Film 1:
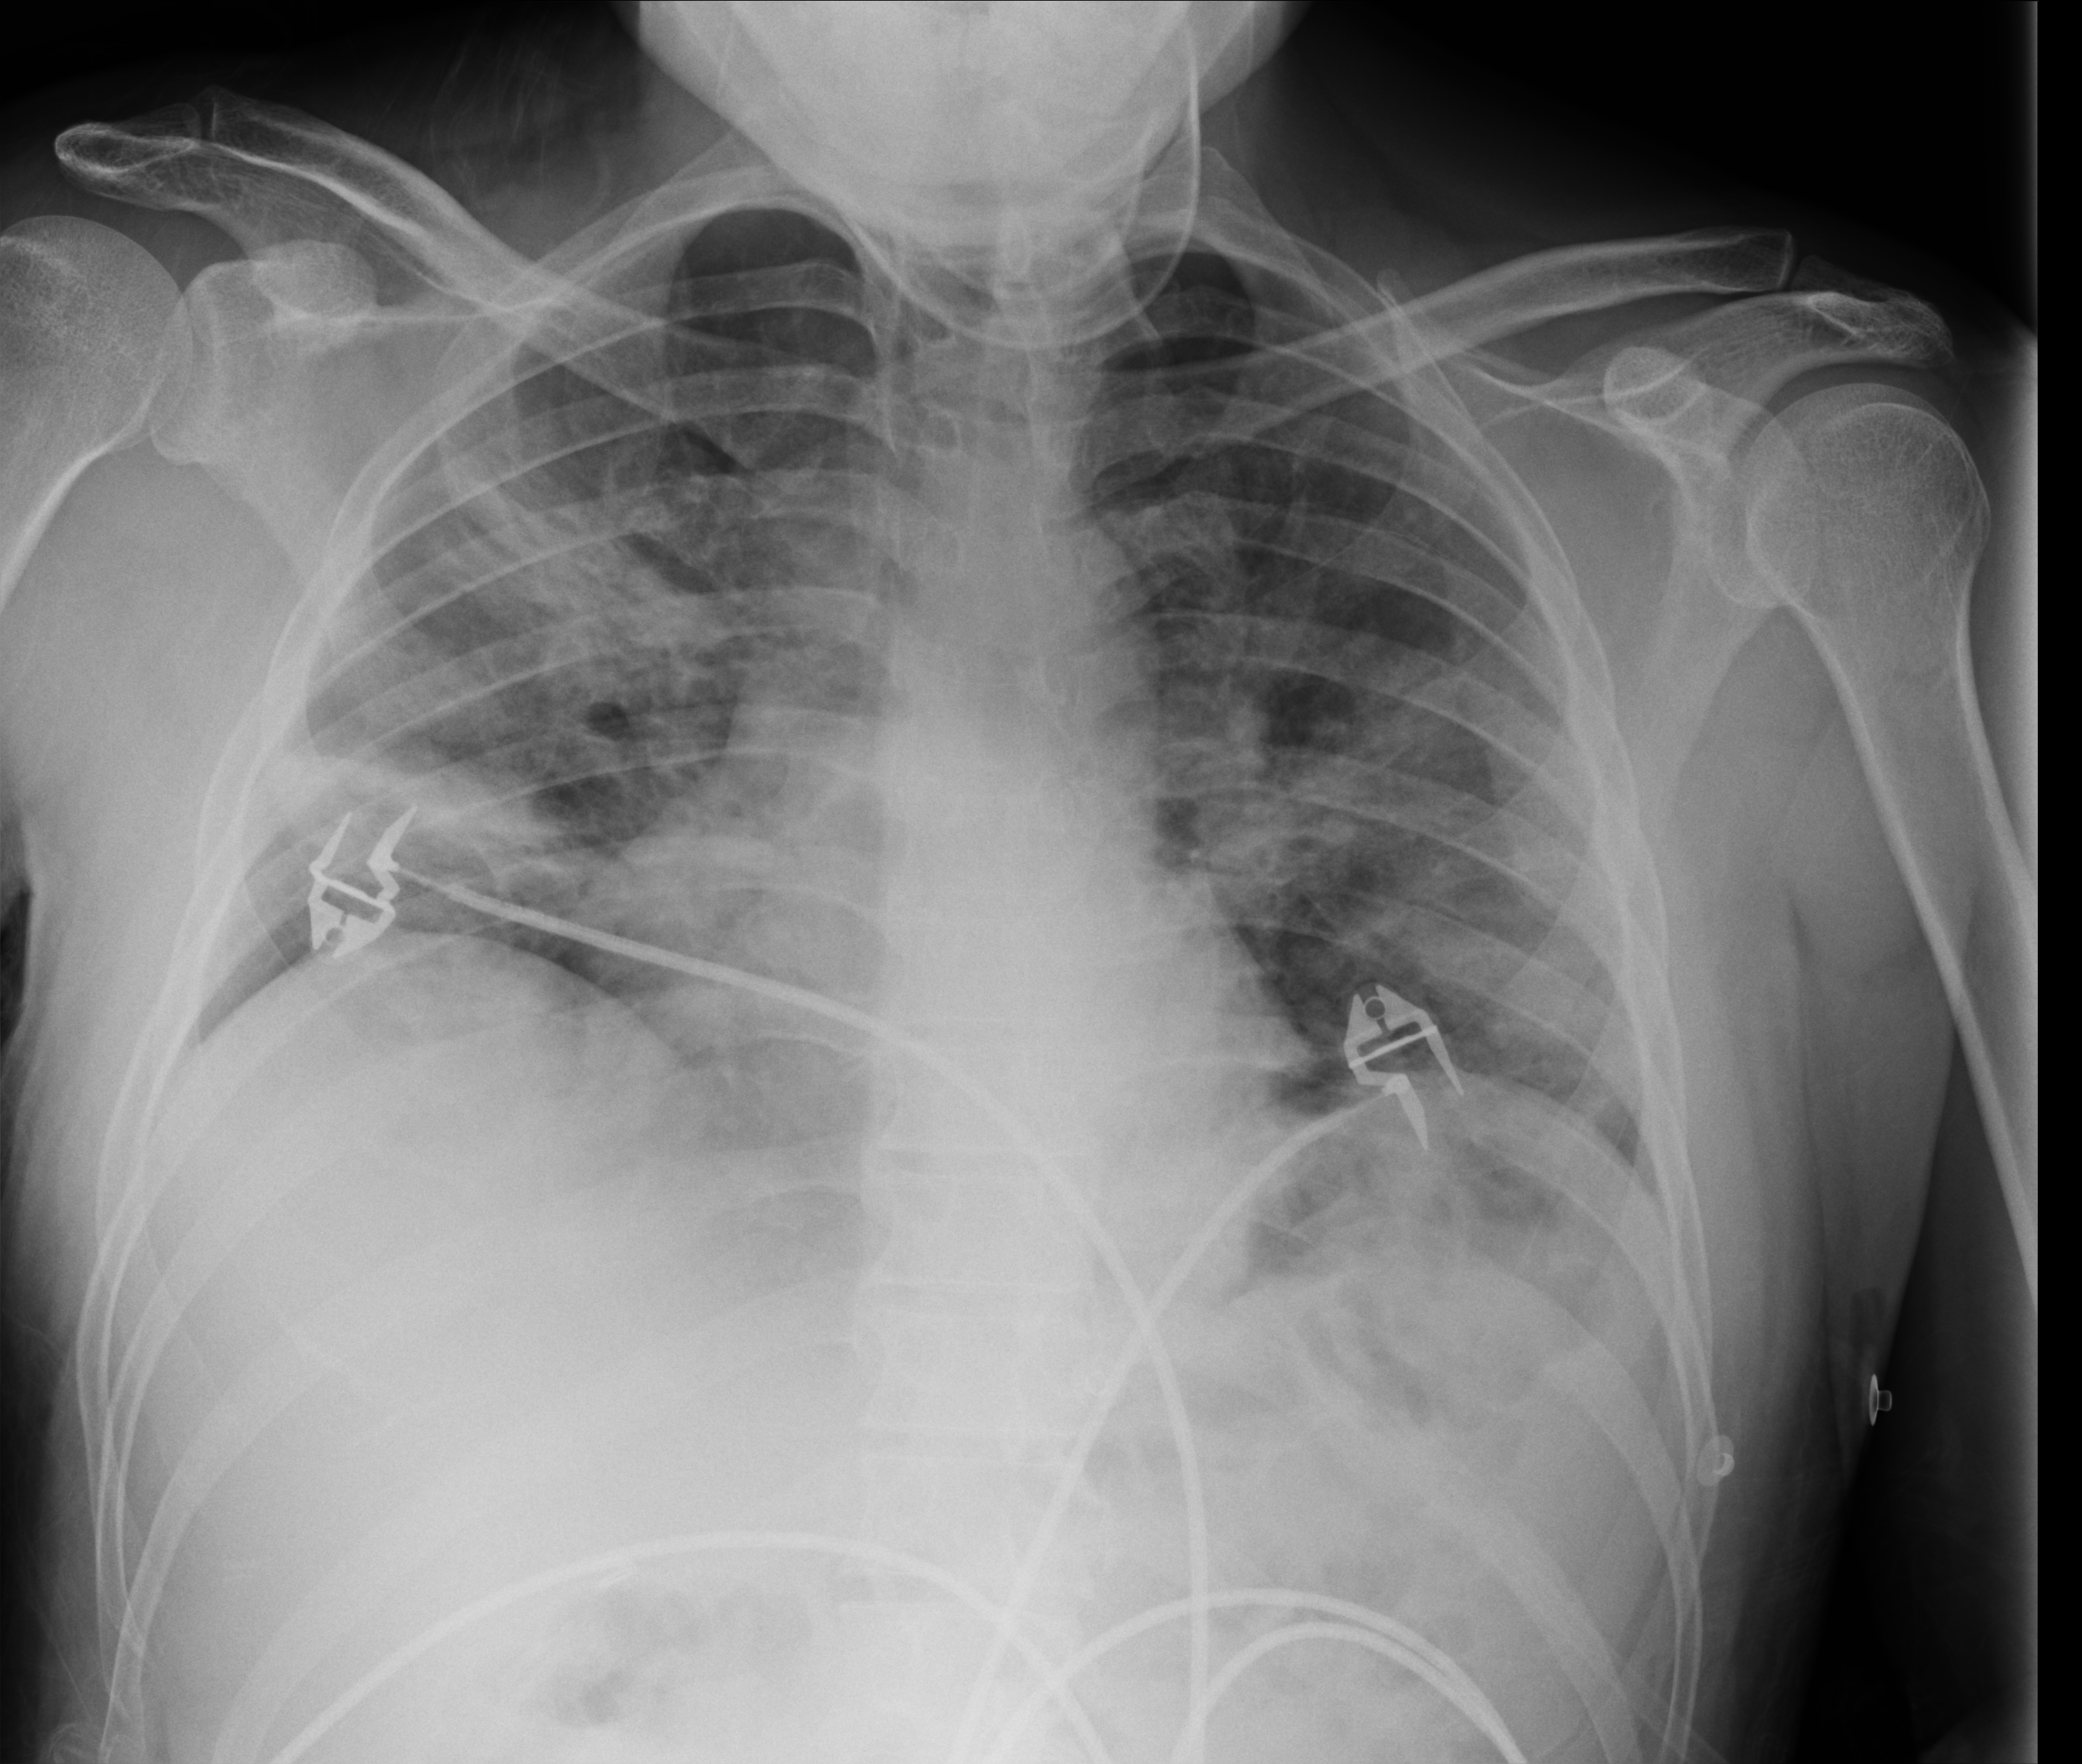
Frontal chest radiograph.
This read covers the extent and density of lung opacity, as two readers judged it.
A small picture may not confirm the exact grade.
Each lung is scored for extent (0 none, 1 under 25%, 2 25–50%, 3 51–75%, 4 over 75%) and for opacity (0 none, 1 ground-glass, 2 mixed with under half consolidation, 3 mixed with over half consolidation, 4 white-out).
Reader 1: extent right 3, left 2 (total 5); opacity right 2, left 1 (total 3).
Reader 2: extent right 3, left 2 (total 5); opacity right 2, left 1 (total 3).
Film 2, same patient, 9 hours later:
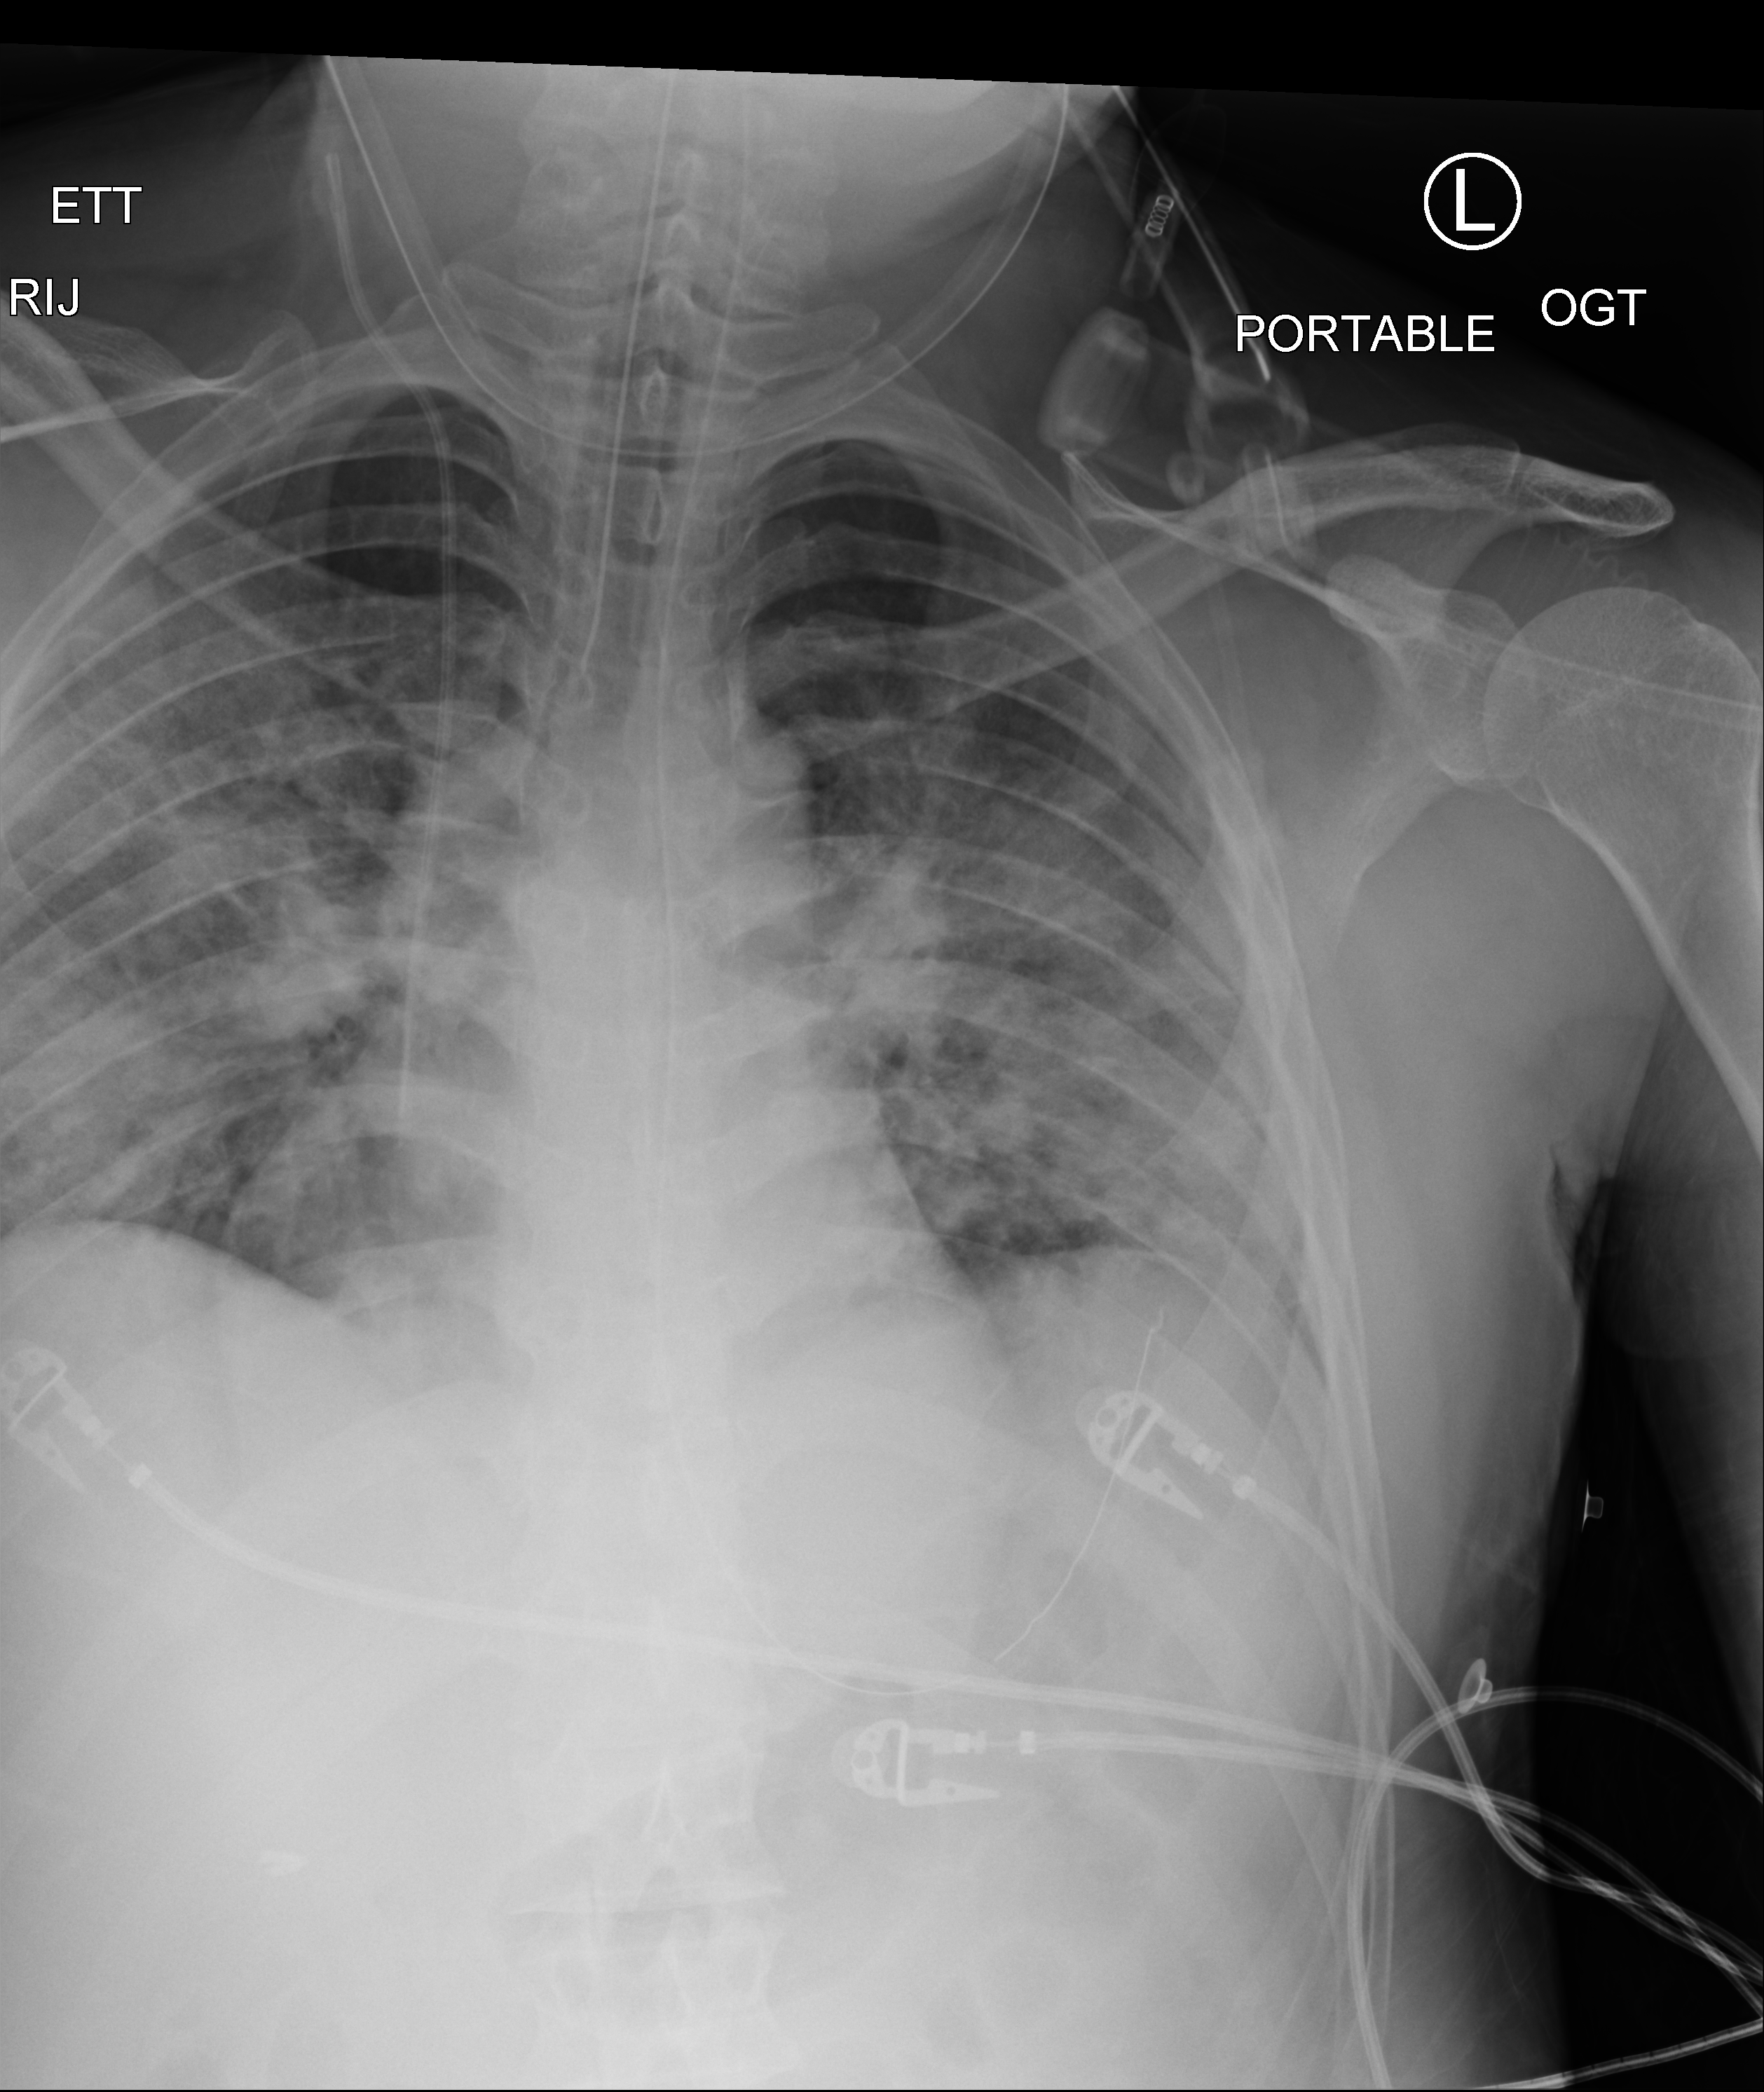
Reader 1: extent right 3, left 3 (total 6); opacity right 3, left 2 (total 5).
Reader 2: extent right 3, left 3 (total 6); opacity right 3, left 2 (total 5).
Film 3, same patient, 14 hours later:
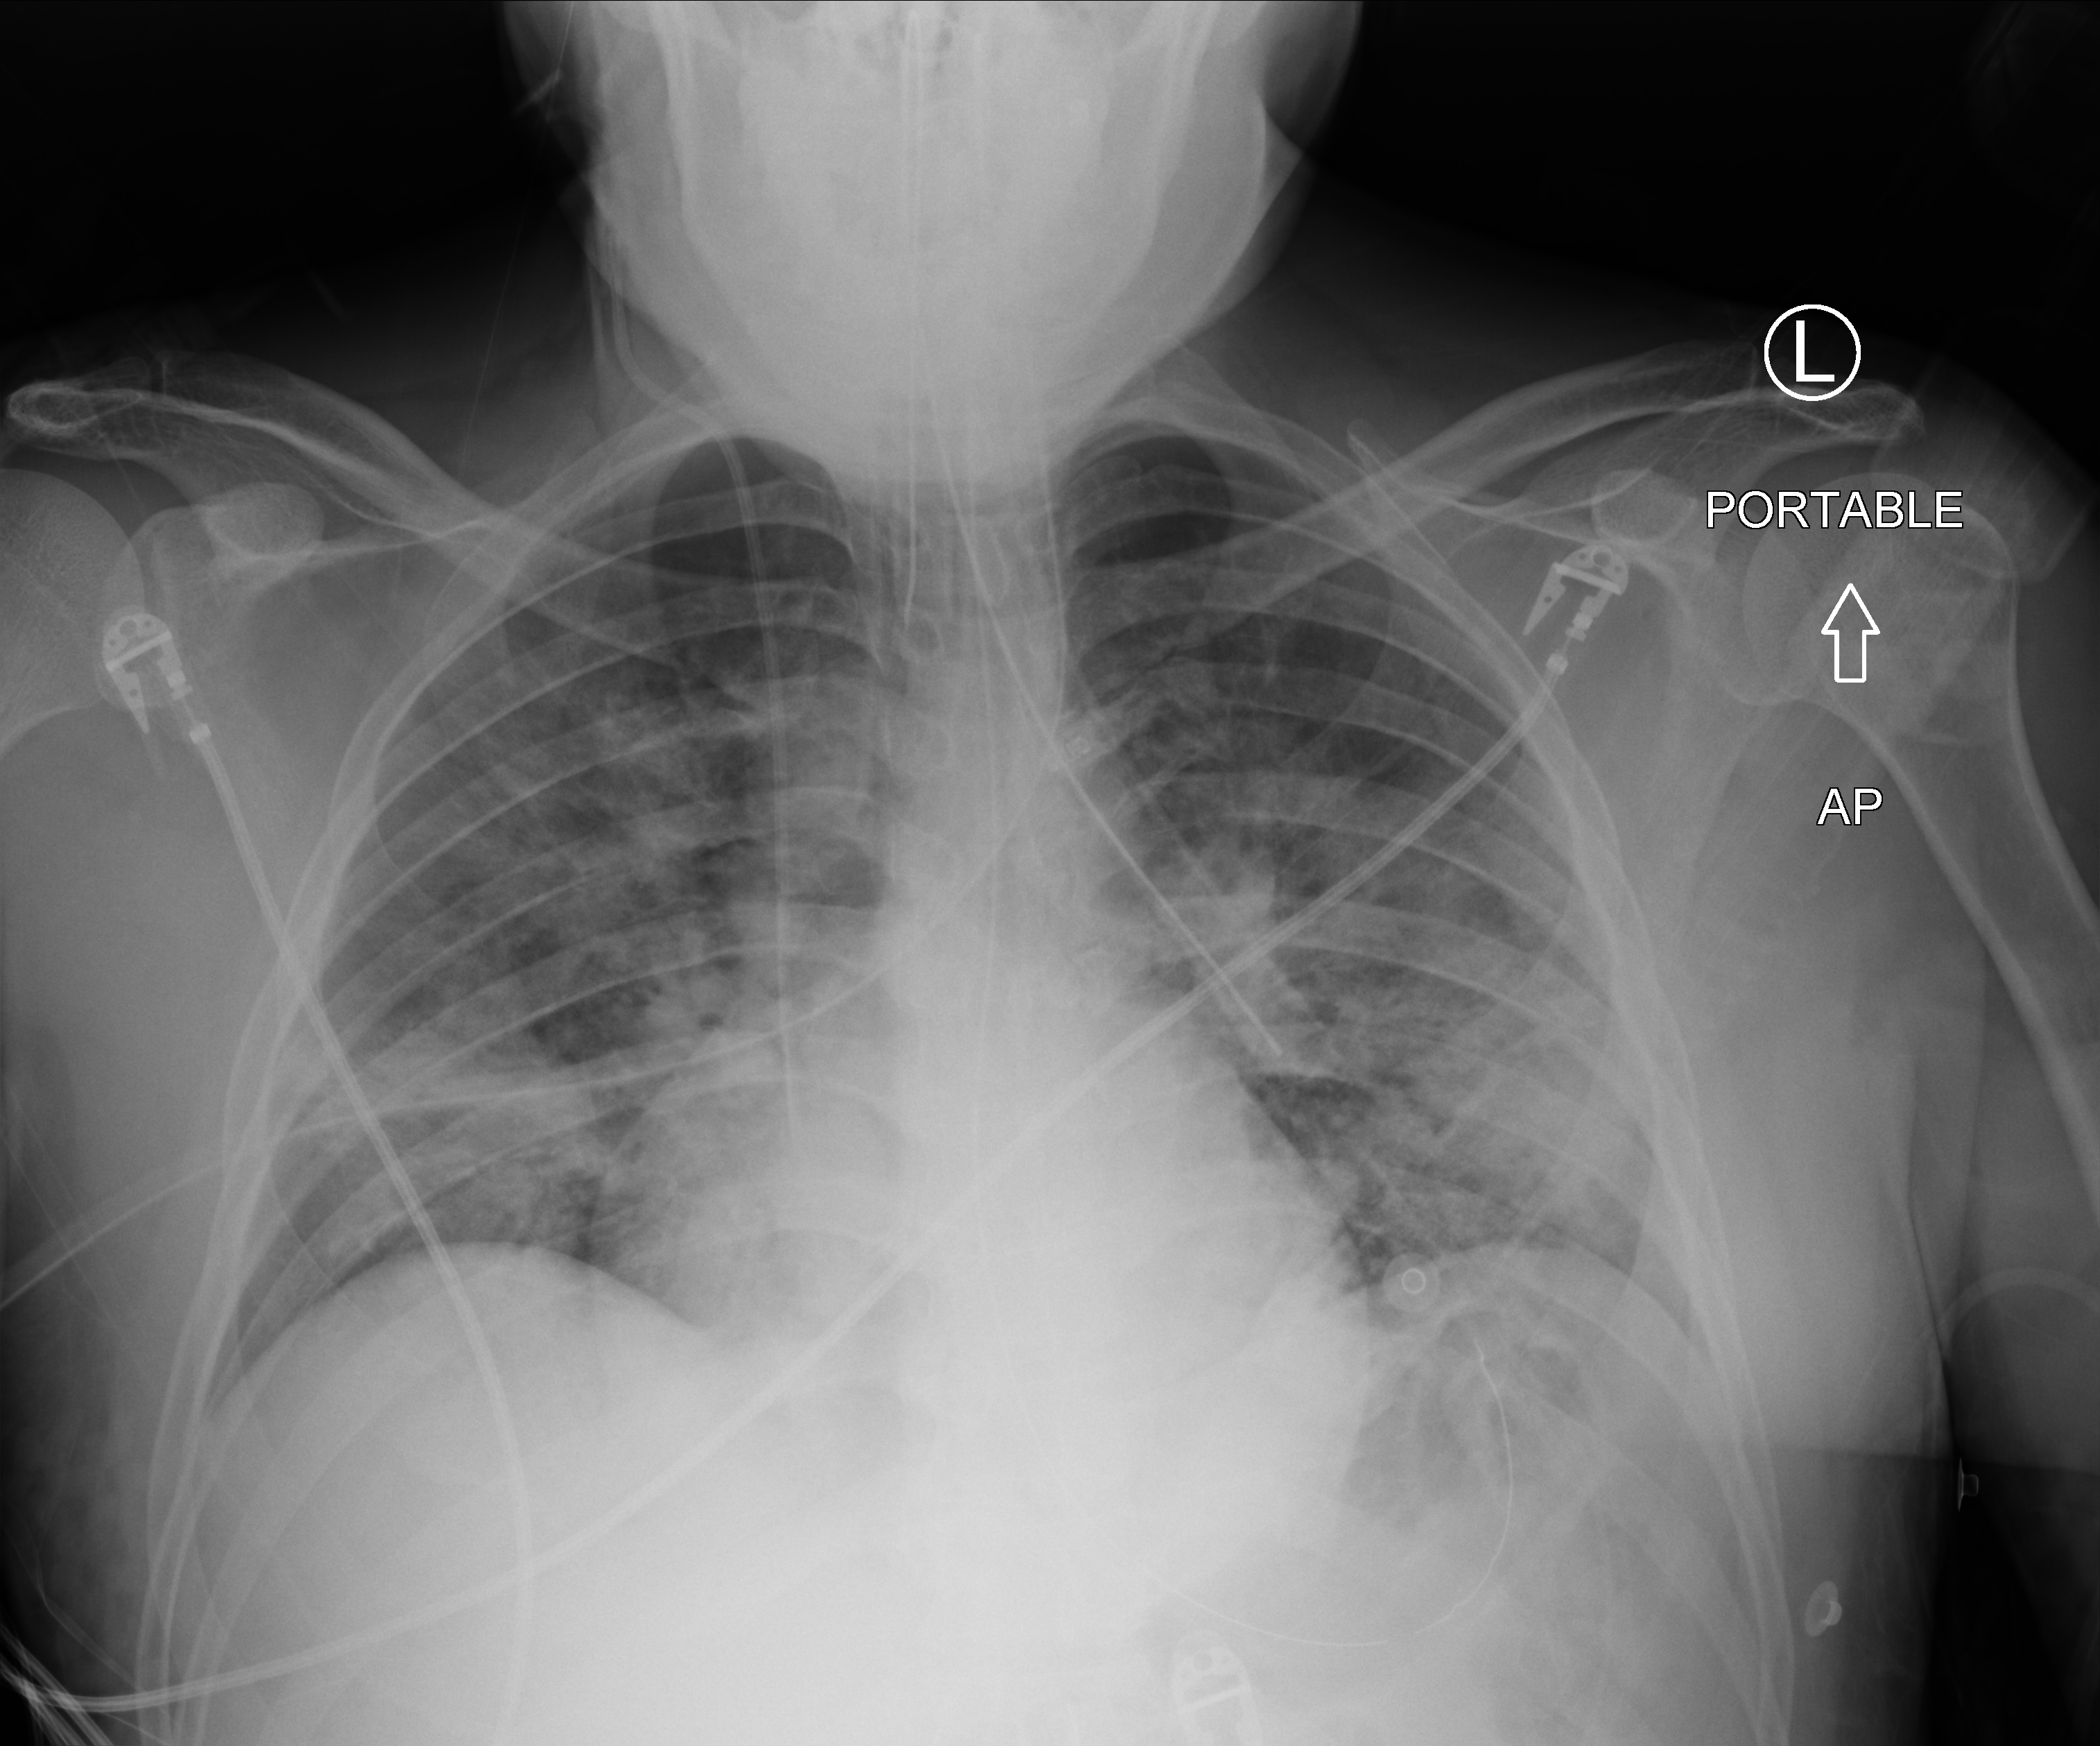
Reader 1: extent right 3, left 3 (total 6); opacity right 2, left 2 (total 4).
Reader 2: extent right 3, left 3 (total 6); opacity right 2, left 2 (total 4).
Mean total extent rose from 5 of 8 on the first film to 6 on the last.